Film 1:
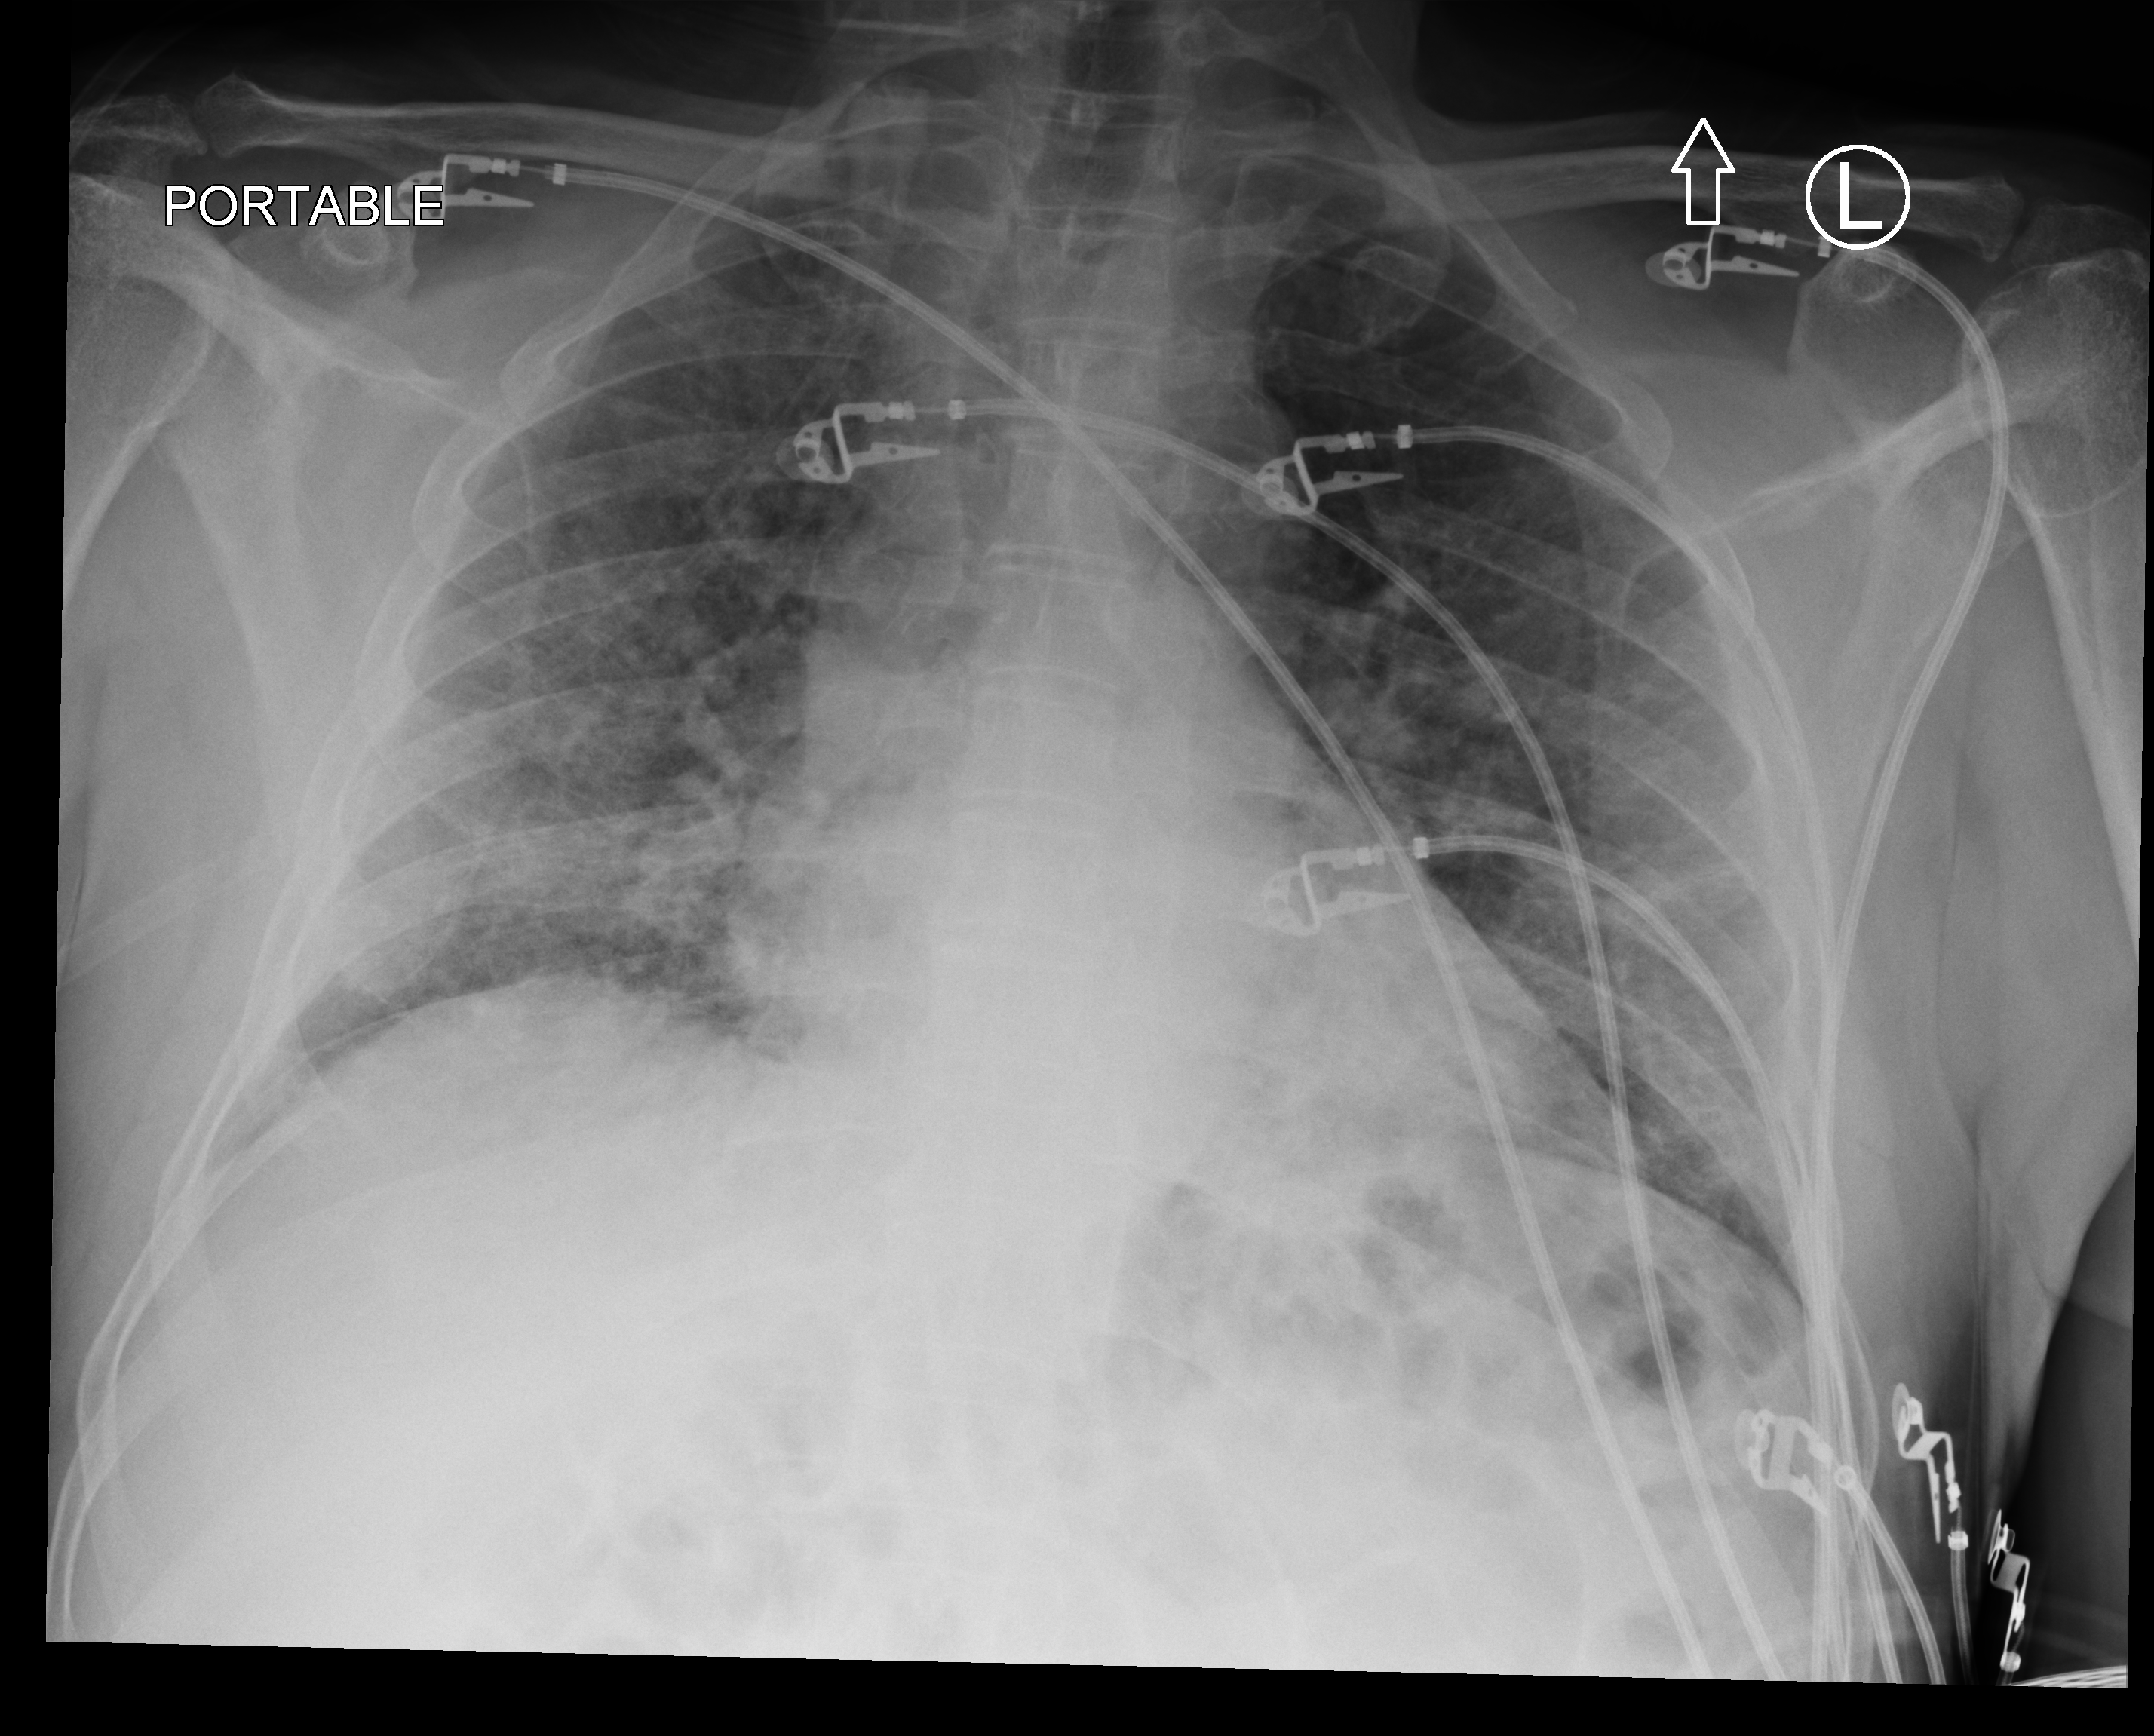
Chest X-ray, frontal view.
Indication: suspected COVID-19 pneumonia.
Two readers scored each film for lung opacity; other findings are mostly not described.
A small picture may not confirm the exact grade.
Right lung: one reader saw ground-glass opacity, involving 25–50%; the other saw mixed opacity, mostly ground-glass, involving 51–75%. Left lung: mixed opacity, mostly ground-glass, involving 25–50%.
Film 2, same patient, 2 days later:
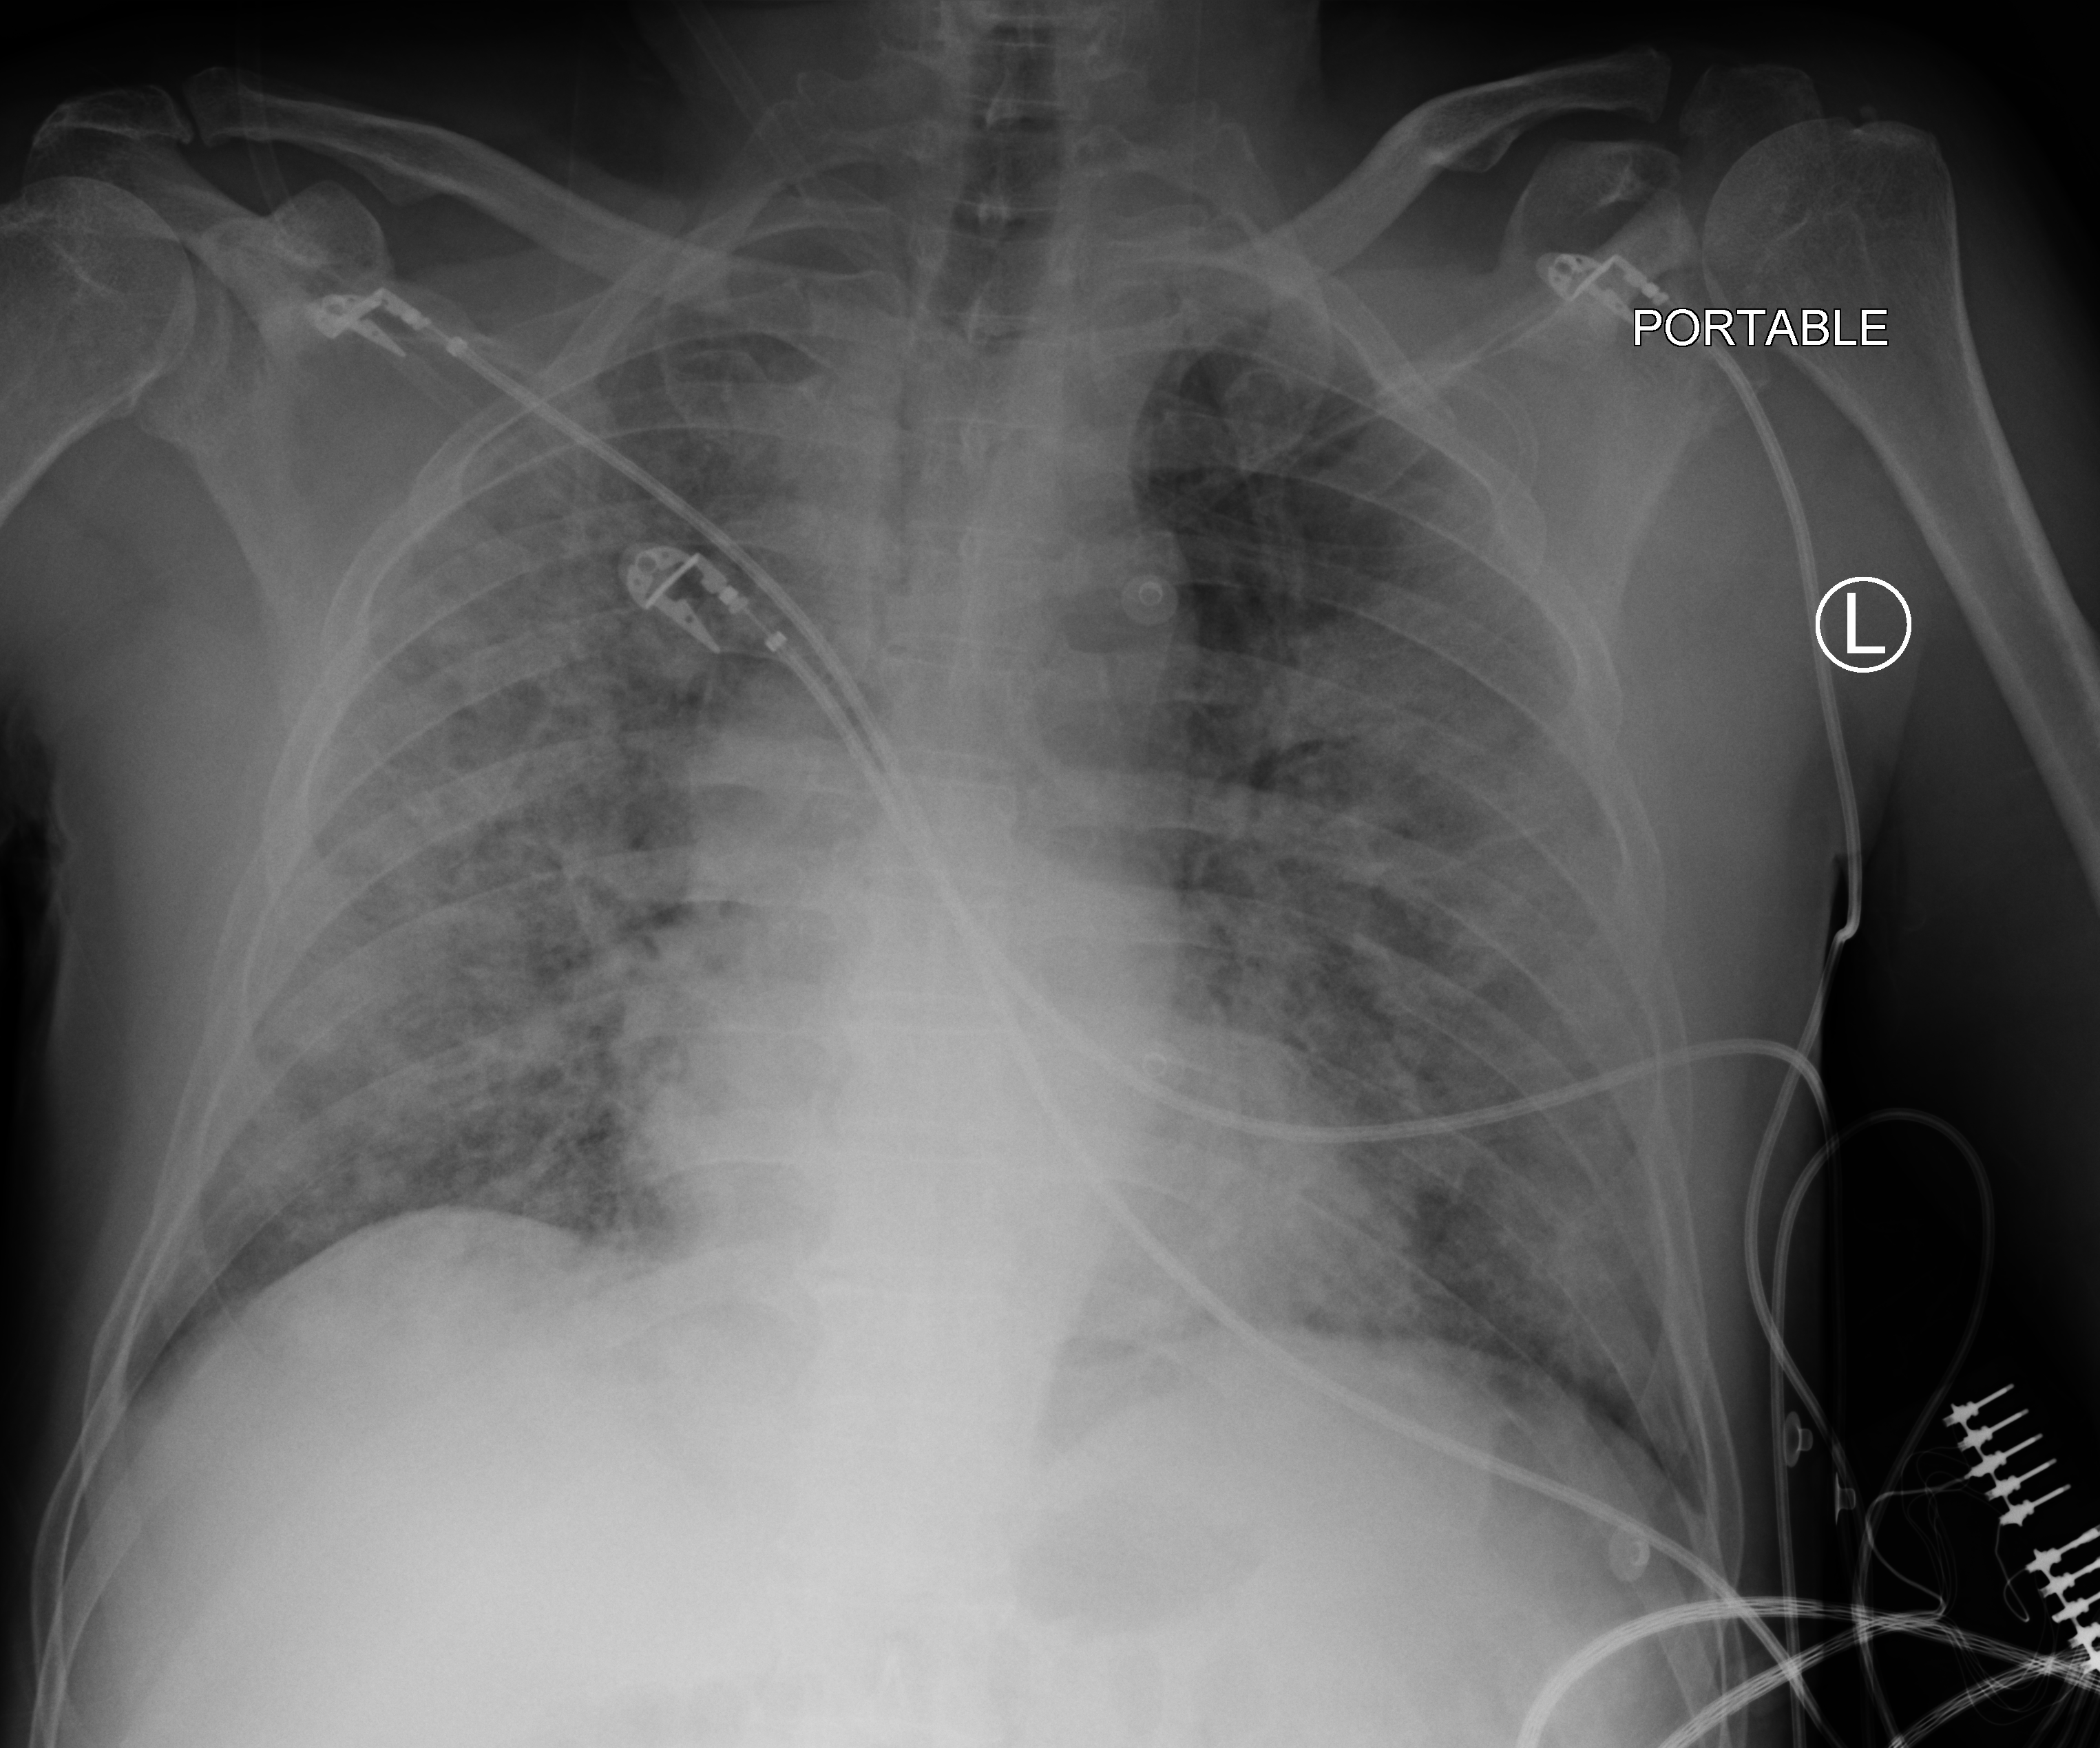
Right lung: one reader saw mixed opacity, mostly ground-glass, involving over 75%; the other saw mixed opacity, mostly consolidation, involving over 75%. Left lung: one reader saw mixed opacity, mostly ground-glass, involving over 75%; the other saw mixed opacity, mostly consolidation, involving over 75%.
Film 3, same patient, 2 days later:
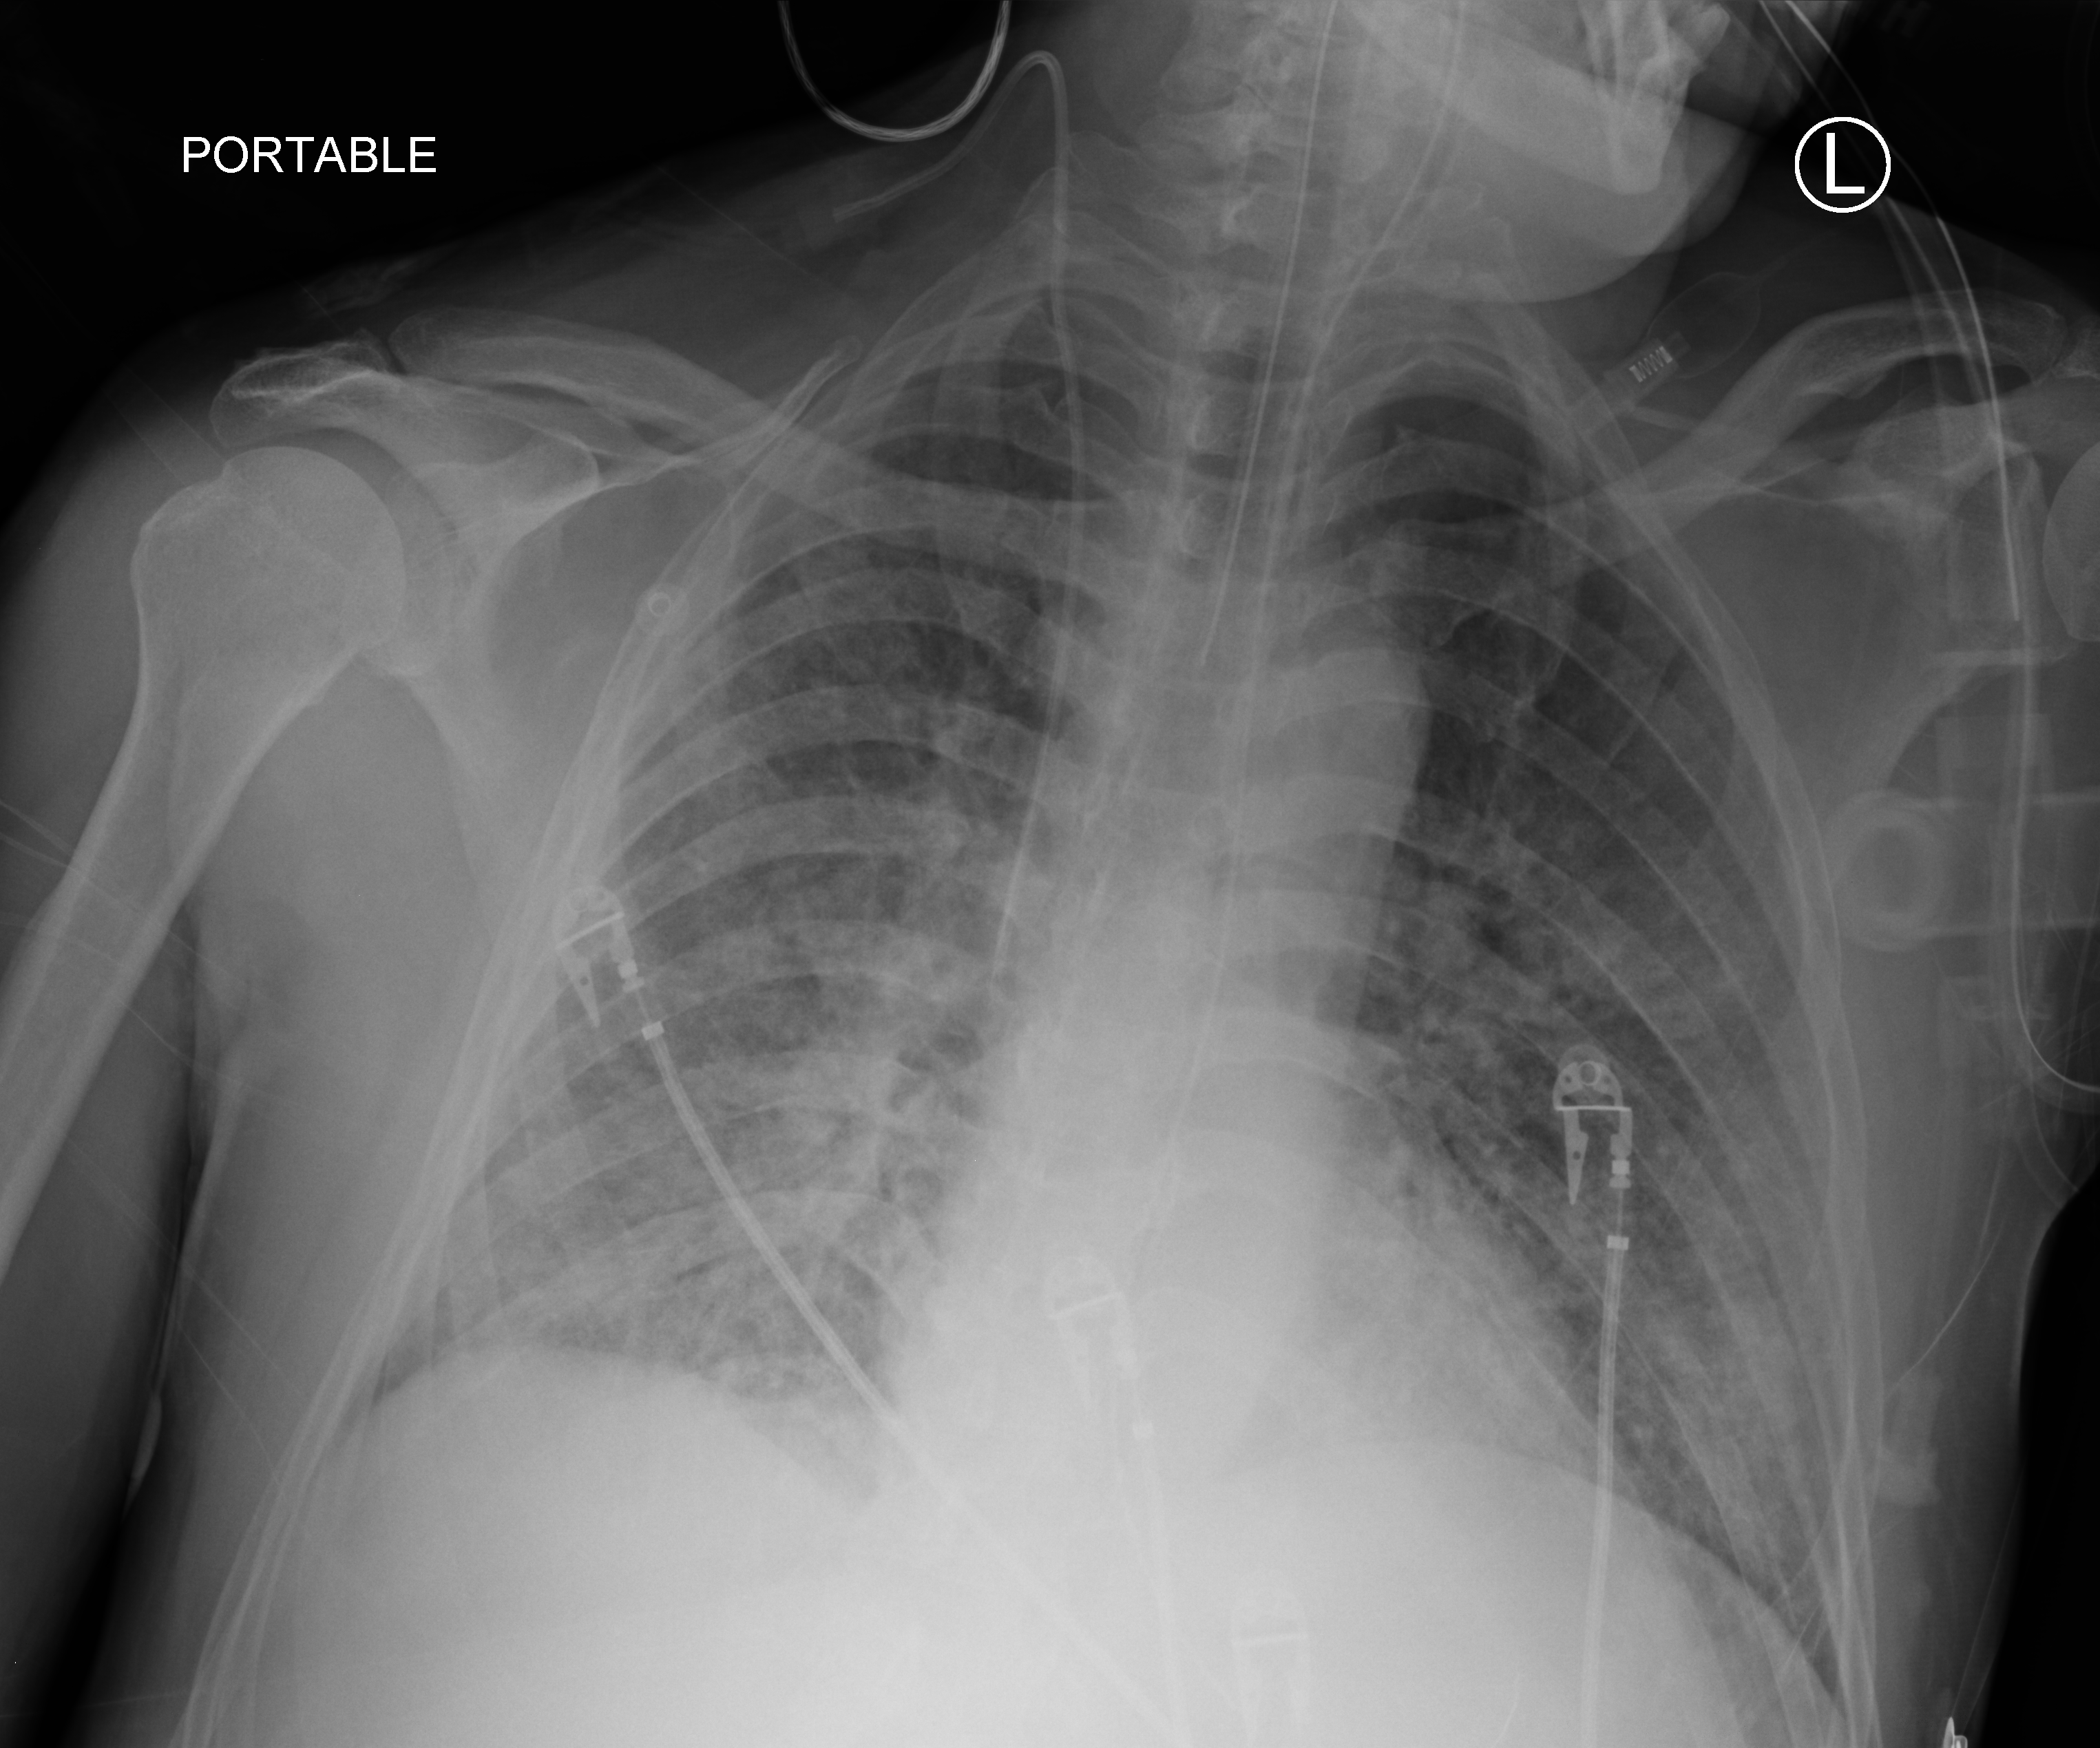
Right lung: one reader saw mixed opacity, mostly ground-glass, involving over 75%; the other saw mixed opacity, mostly consolidation, involving 51–75%. Left lung: one reader saw mixed opacity, mostly ground-glass, involving 51–75%; the other saw mixed opacity, mostly consolidation, involving 51–75%.
From the first film to the last, mean total extent rose from 4.5 to 6.5 of 8.